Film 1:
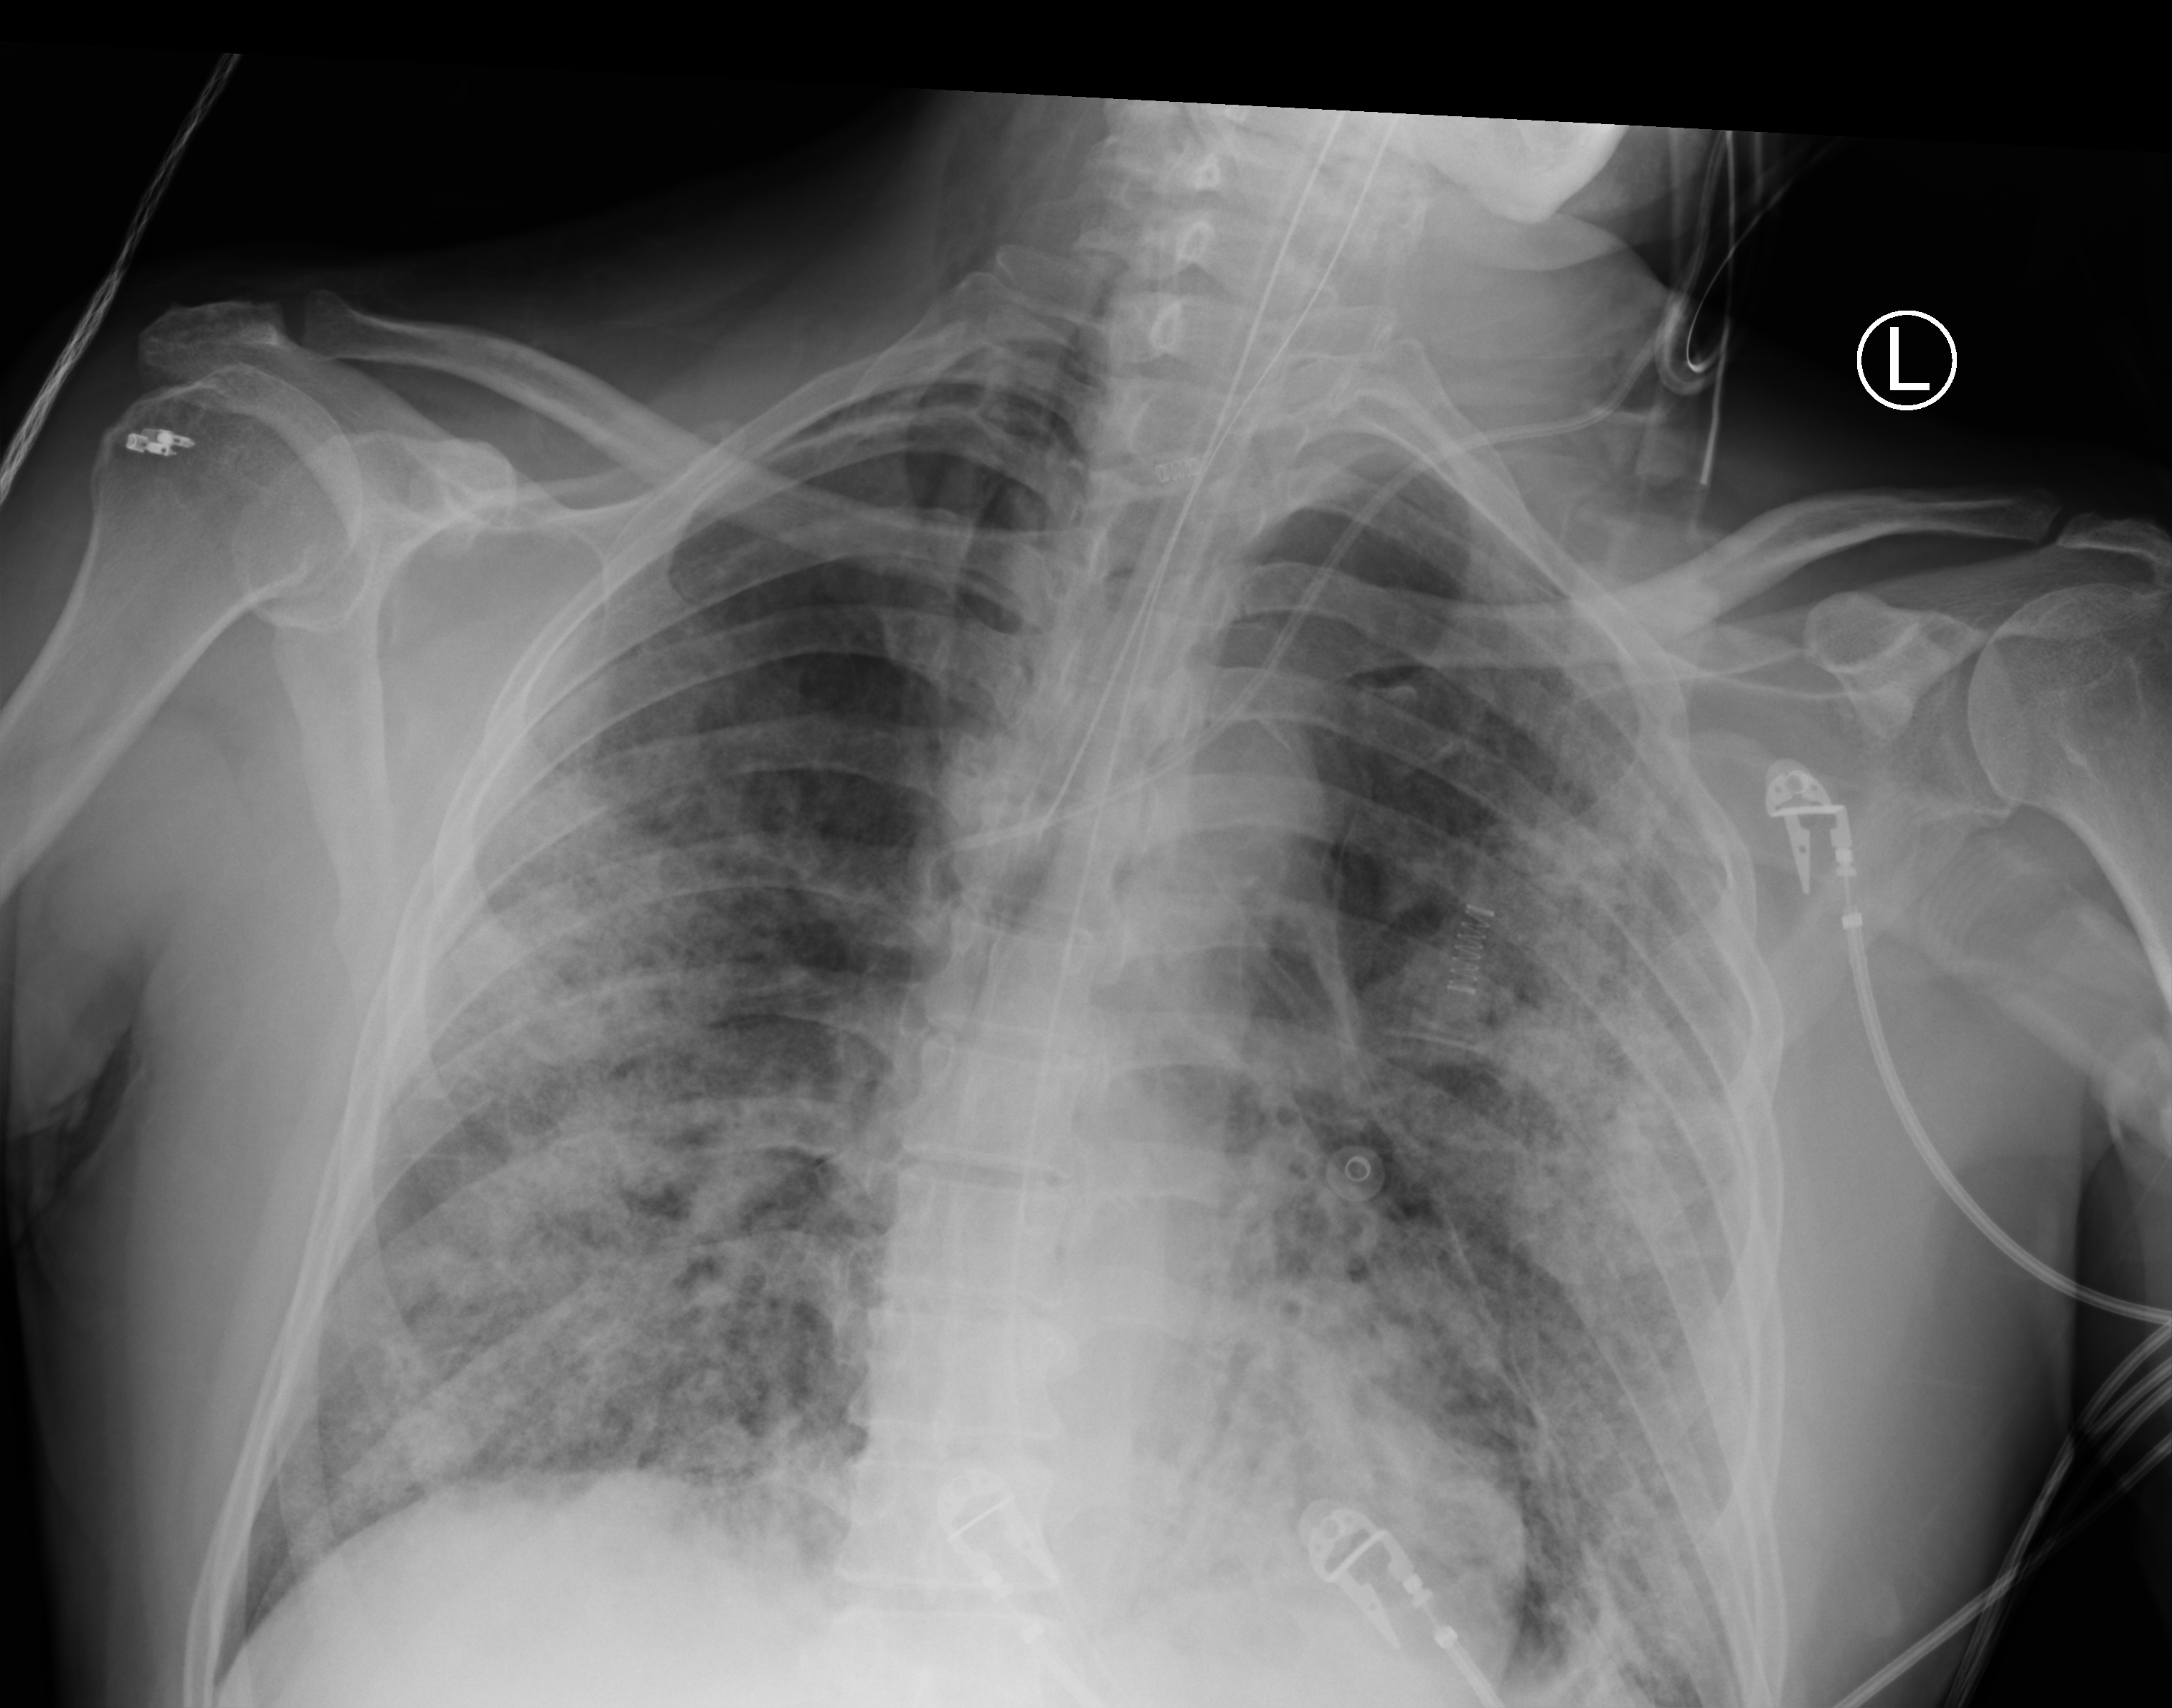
Chest X-ray, frontal view.
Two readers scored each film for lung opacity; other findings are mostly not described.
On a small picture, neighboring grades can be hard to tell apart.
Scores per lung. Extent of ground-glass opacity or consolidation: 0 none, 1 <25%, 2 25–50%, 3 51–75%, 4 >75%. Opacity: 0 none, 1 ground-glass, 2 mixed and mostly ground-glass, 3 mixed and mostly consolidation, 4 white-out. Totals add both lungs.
Reader 1: extent right 3, left 3 (total 6); opacity right 3, left 3 (total 6).
Reader 2: extent right 4, left 4 (total 8); opacity right 3, left 3 (total 6).
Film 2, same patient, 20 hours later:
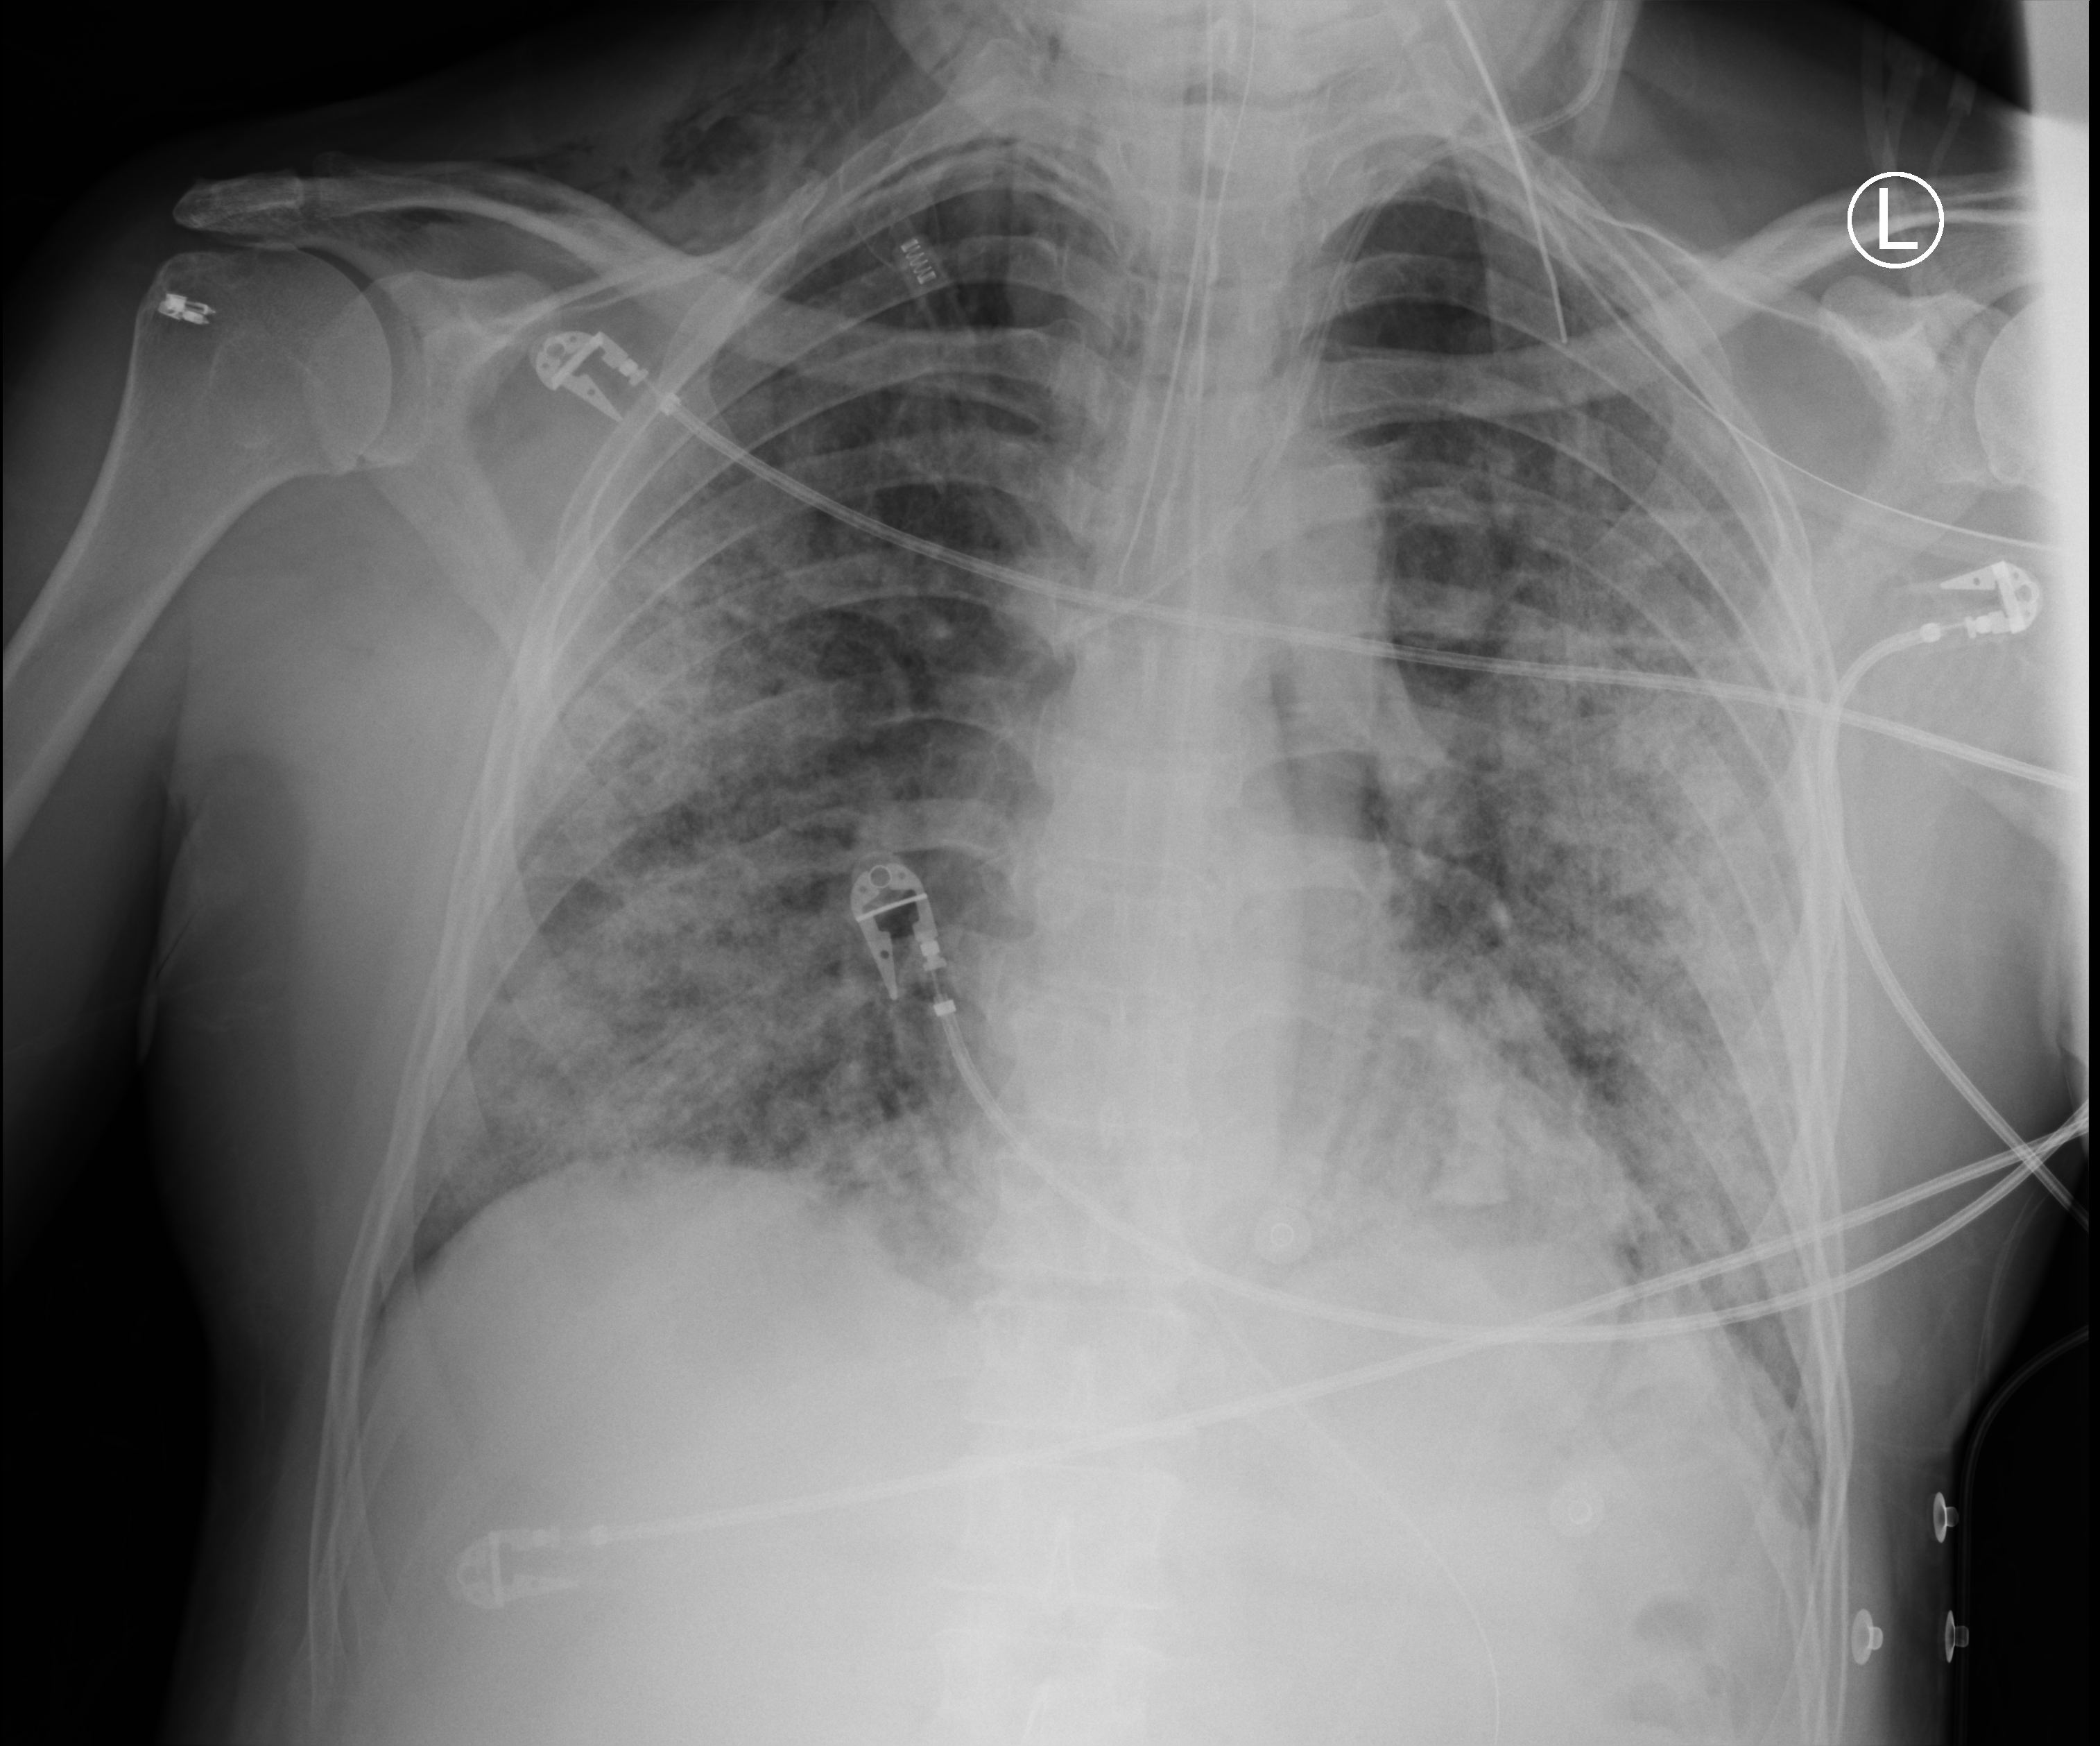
Reader 1: extent right 3, left 3 (total 6); opacity right 3, left 3 (total 6).
Reader 2: extent right 4, left 4 (total 8); opacity right 3, left 3 (total 6).
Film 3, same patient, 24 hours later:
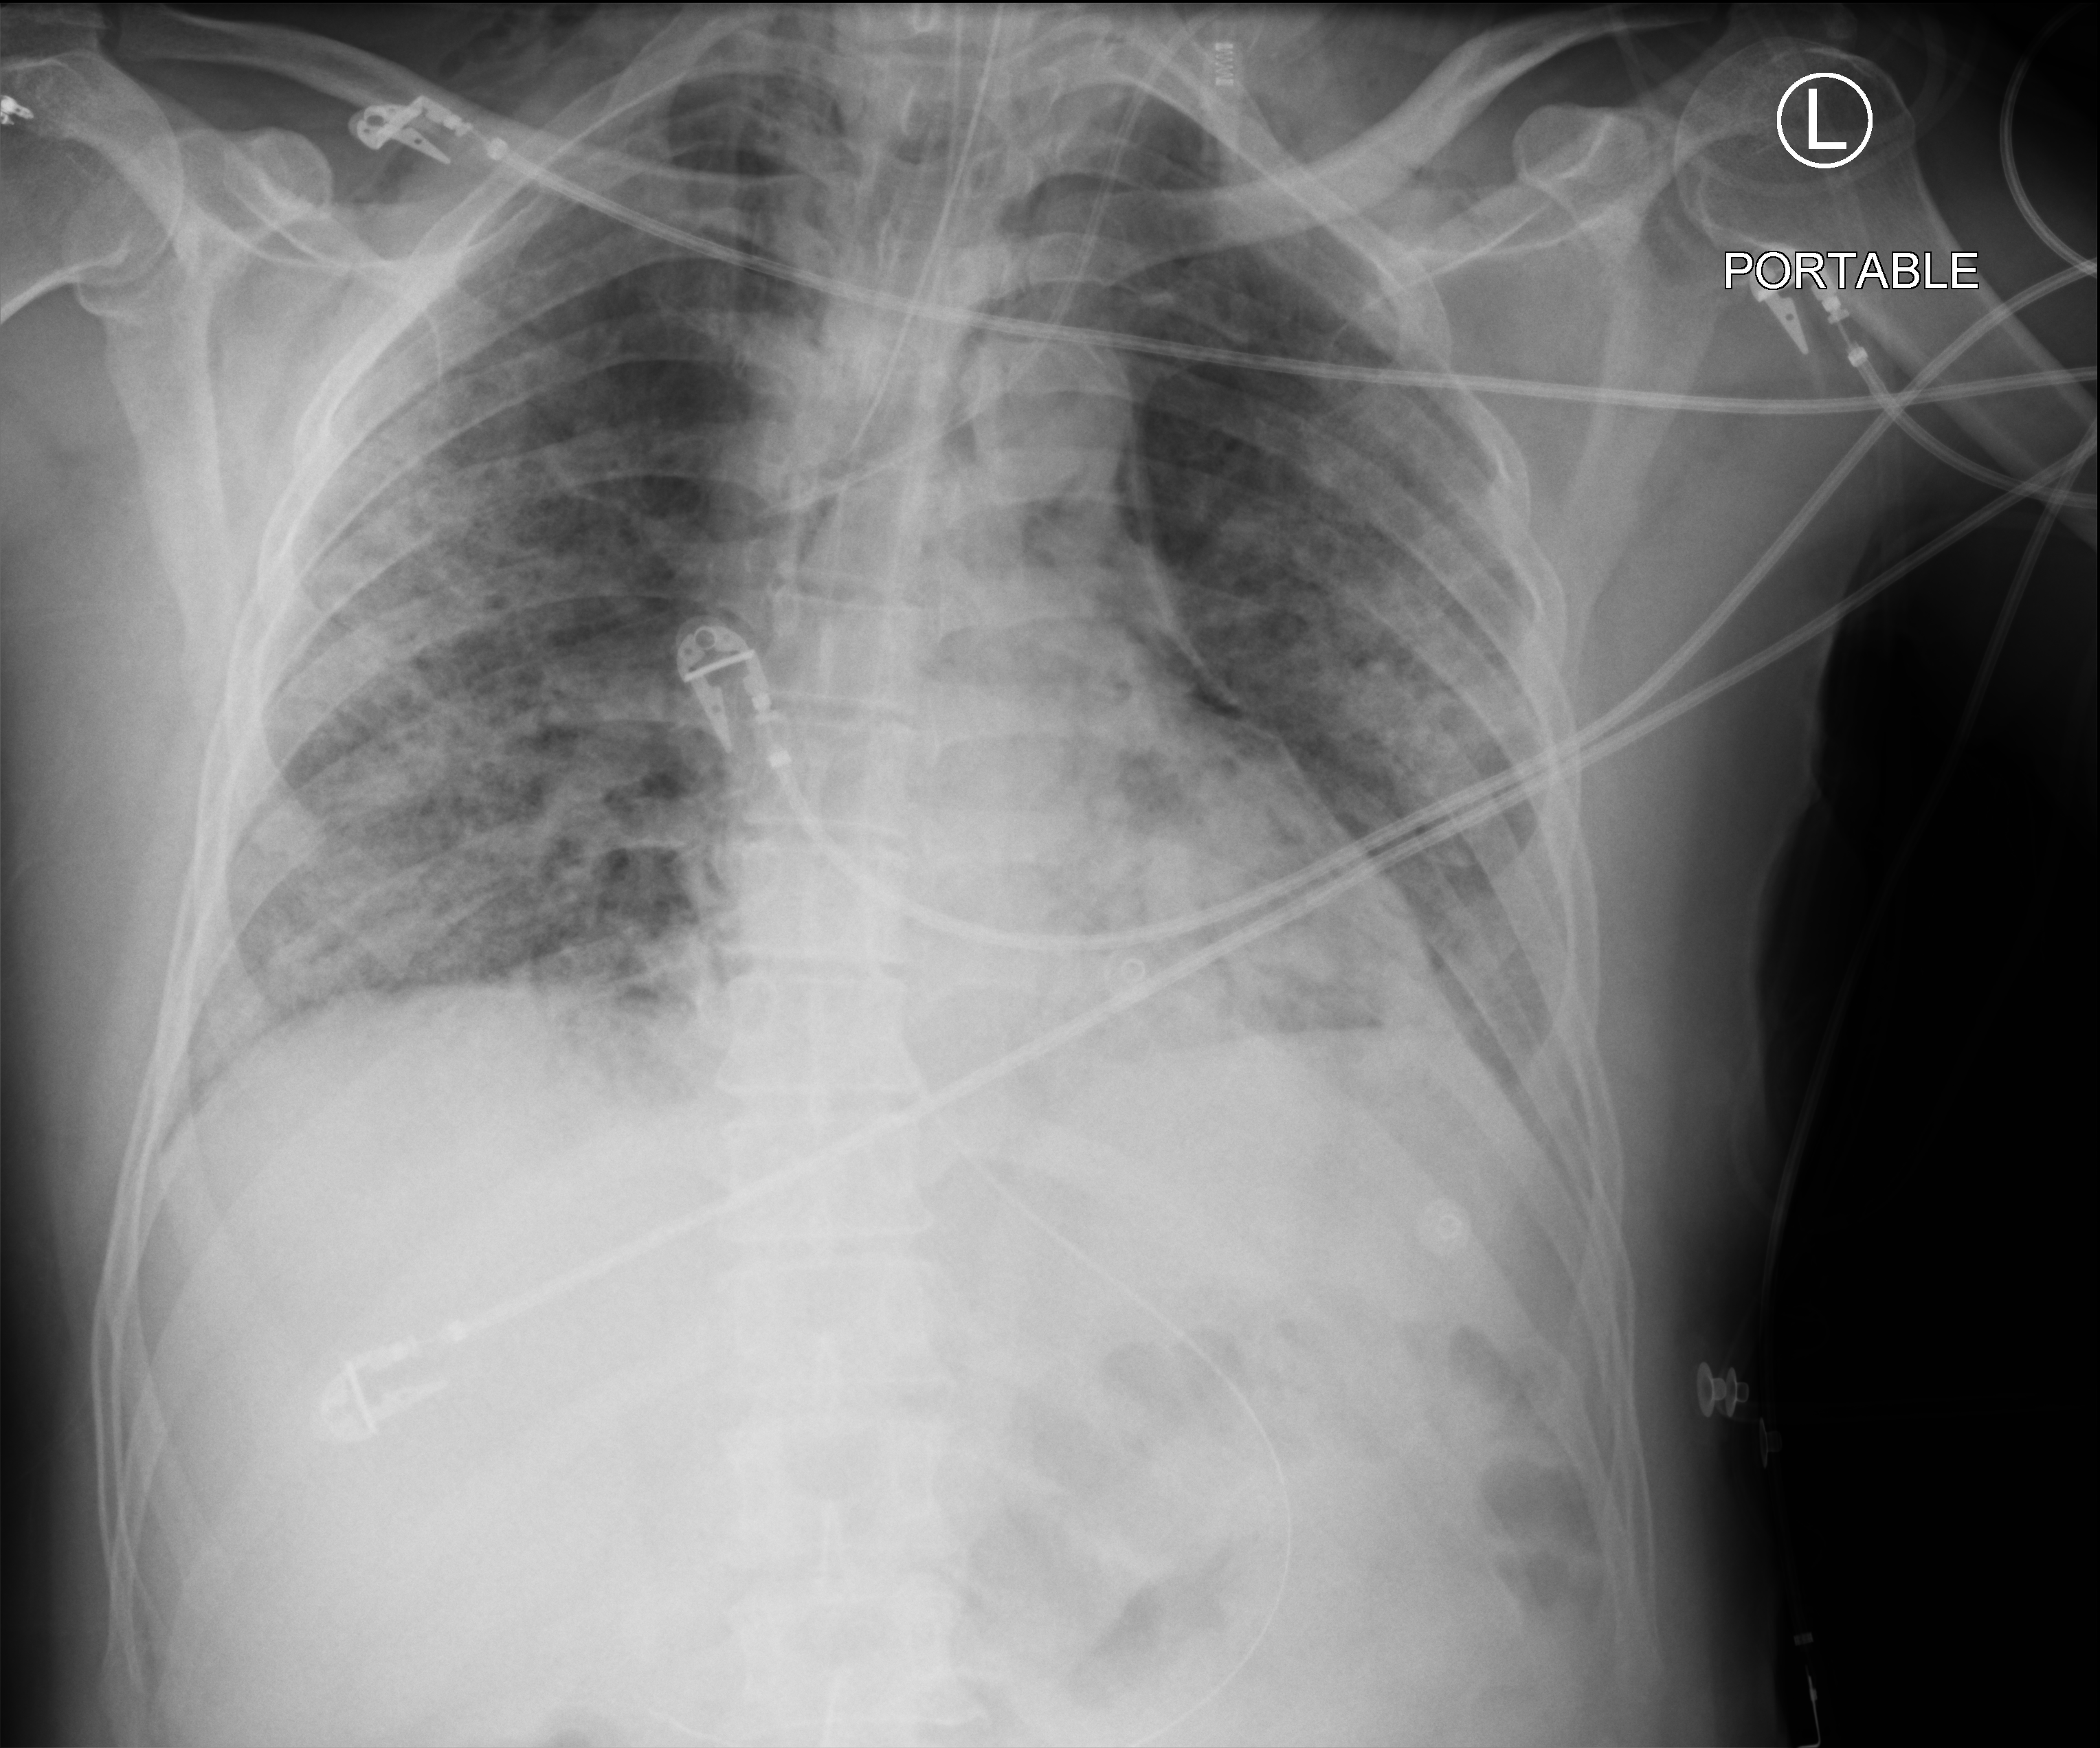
Reader 1: extent right 3, left 3 (total 6); opacity right 3, left 3 (total 6).
Reader 2: extent right 4, left 4 (total 8); opacity right 3, left 3 (total 6).
Mean total extent is 7 of 8 on both the first and the last film.